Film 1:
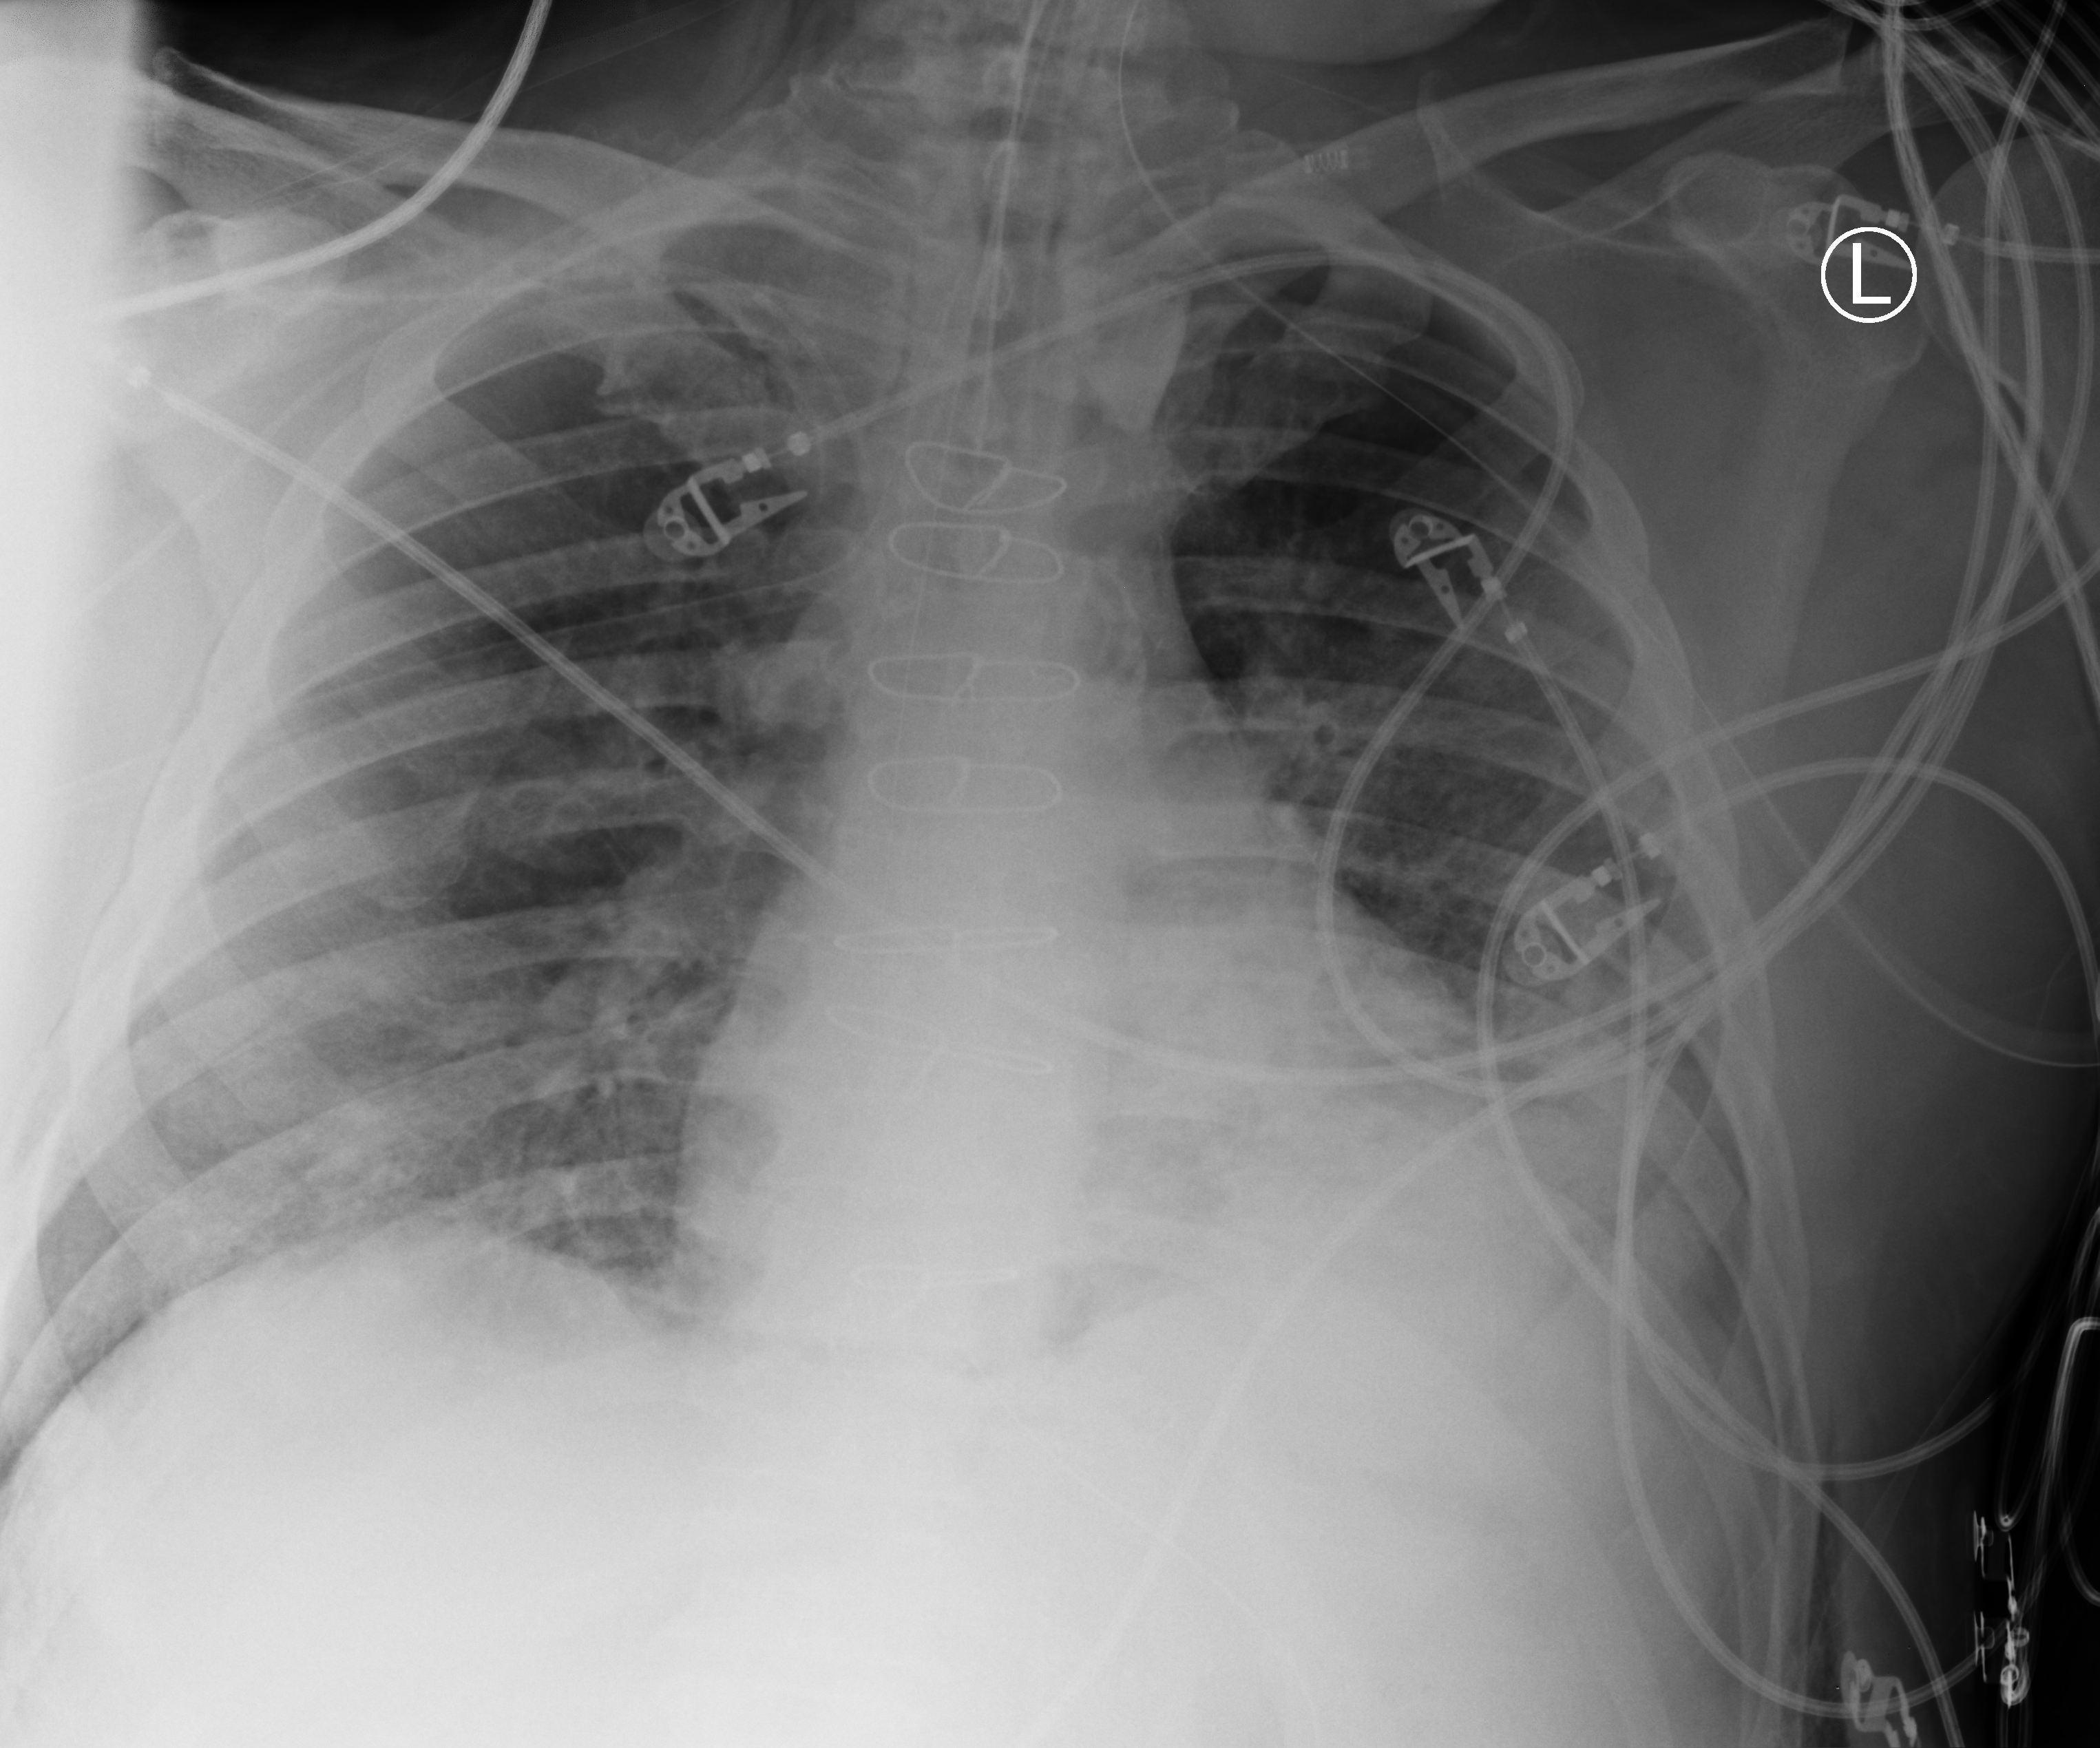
Chest X-ray, frontal view.
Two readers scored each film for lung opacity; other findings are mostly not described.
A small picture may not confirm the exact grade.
Right lung: ground-glass opacity, involving 25–50%. Left lung: mixed opacity, mostly consolidation, involving 25–75% (readers differ).
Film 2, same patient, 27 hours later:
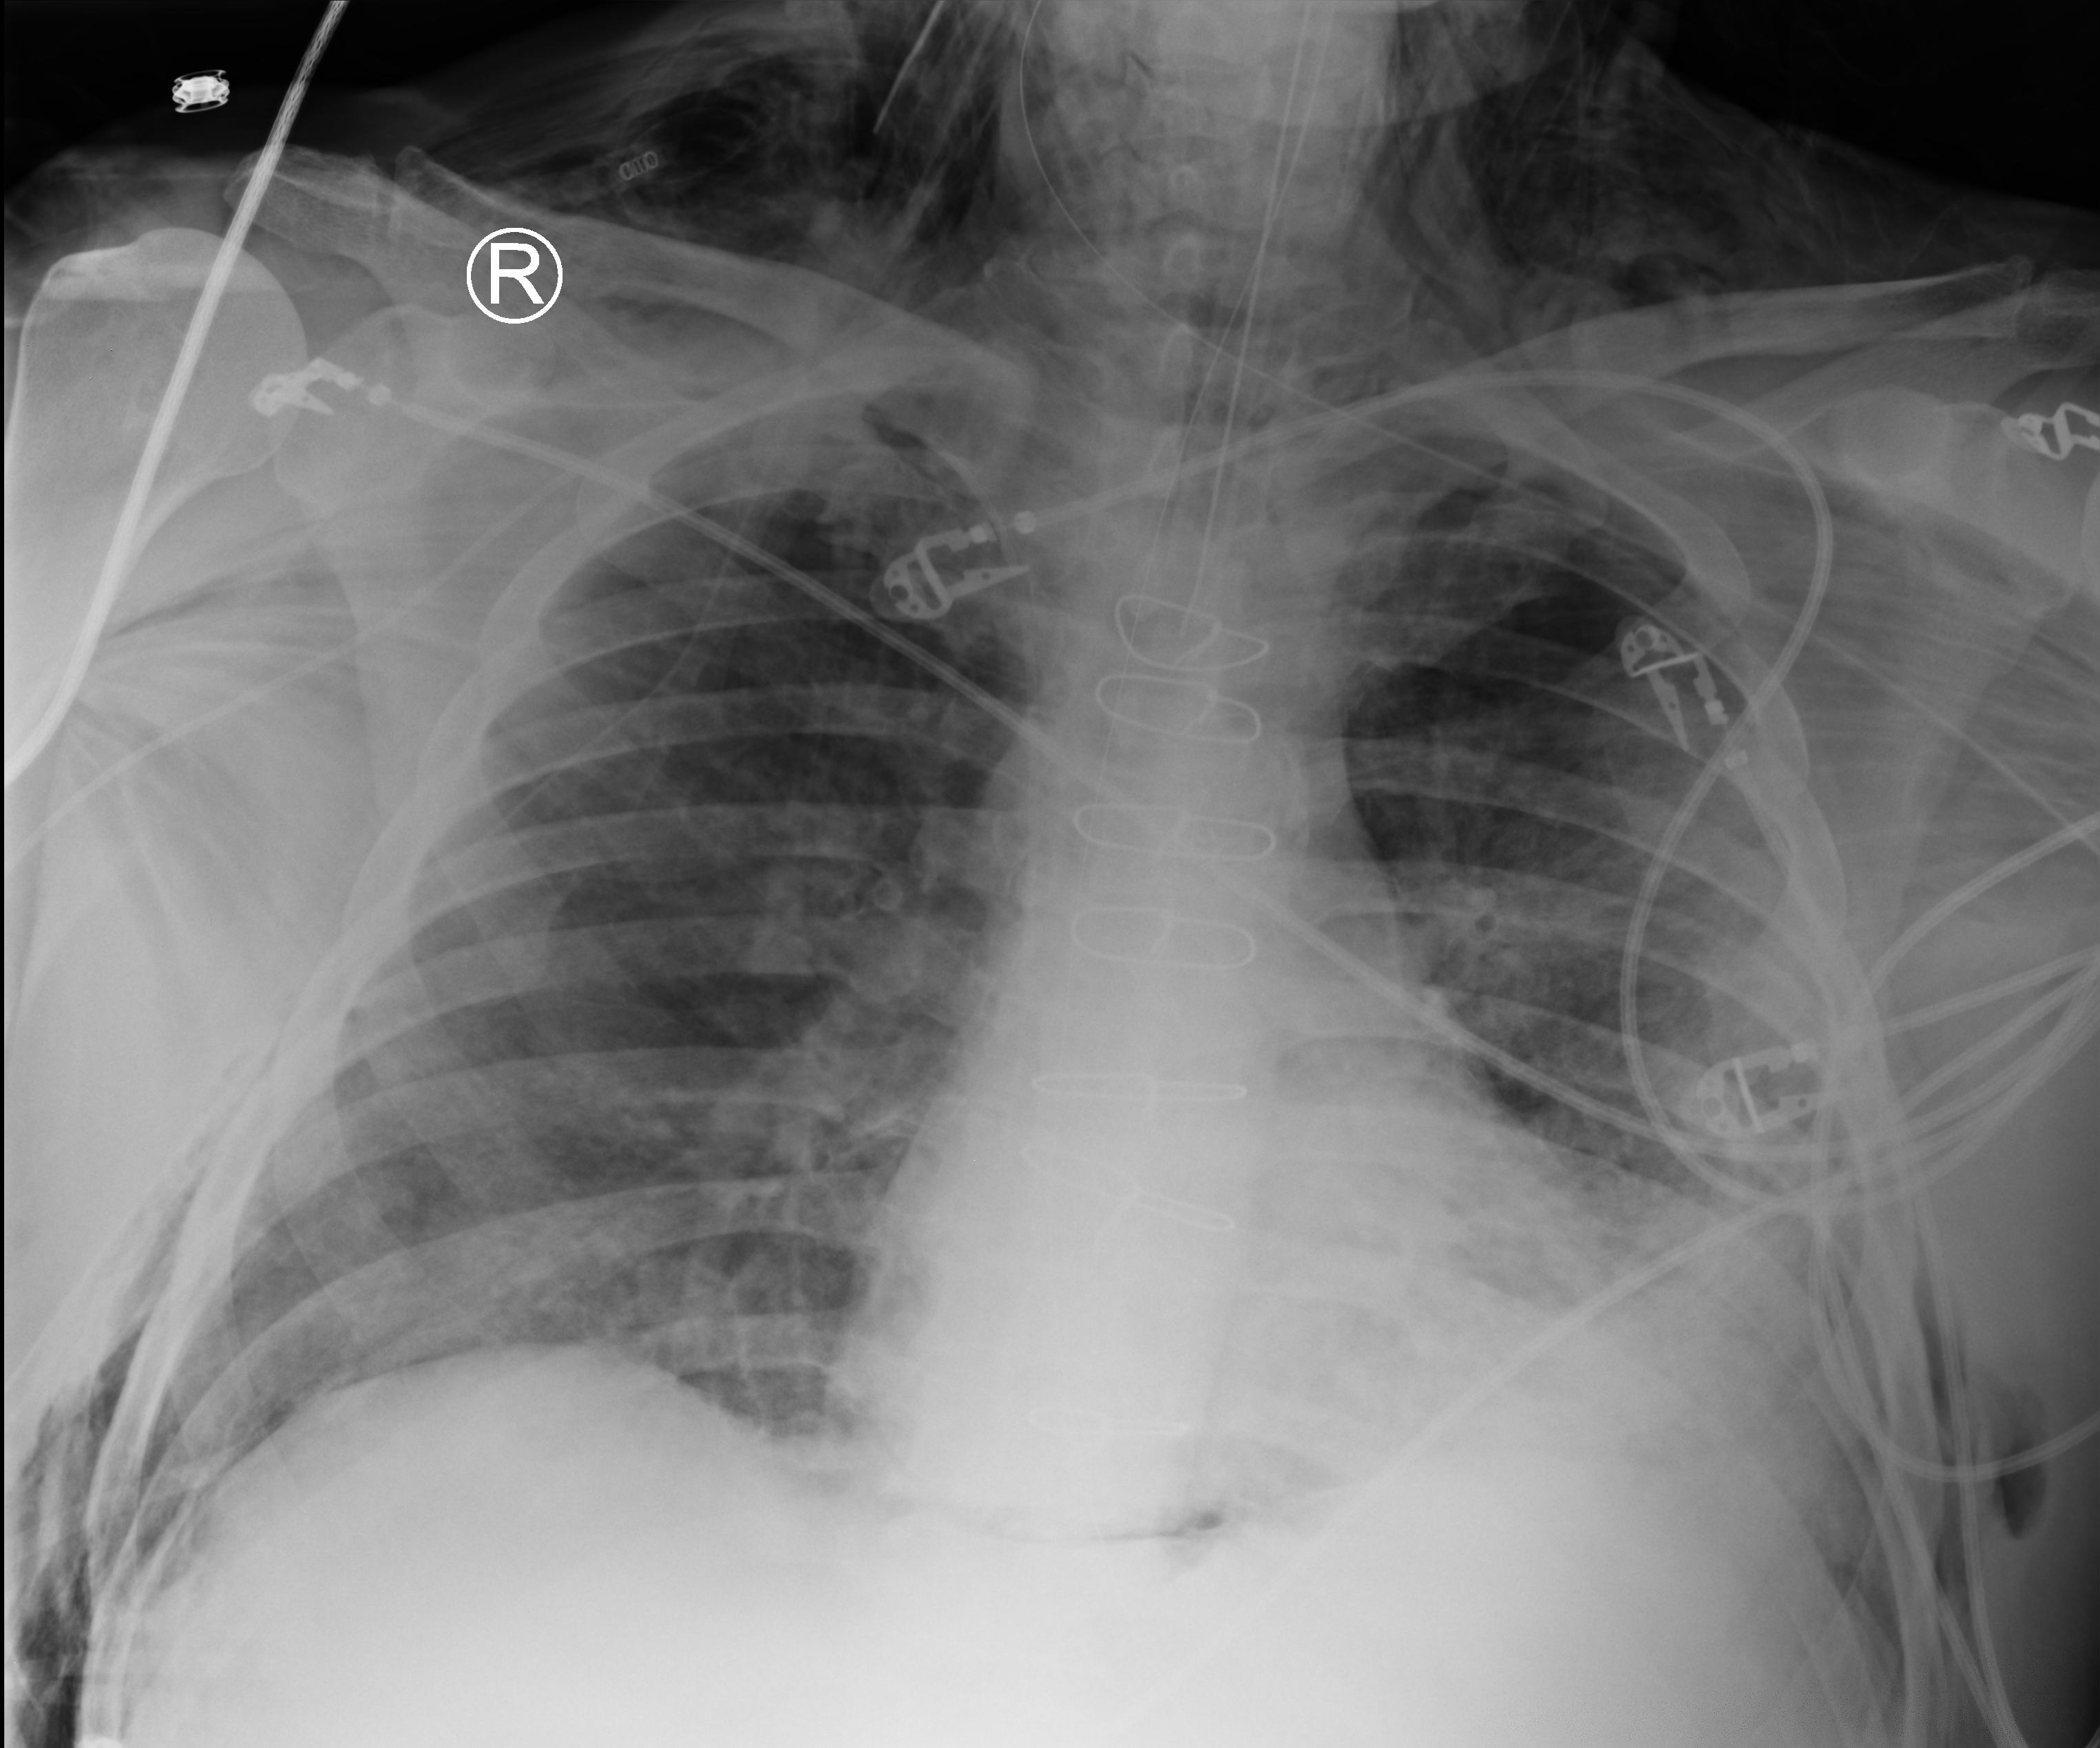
Right lung: ground-glass opacity, involving up to 50% (readers differ). Left lung: mixed opacity, mostly consolidation, involving 25–75% (readers differ).
From the first film to the last, mean total extent fell from 4.5 to 4 of 8.